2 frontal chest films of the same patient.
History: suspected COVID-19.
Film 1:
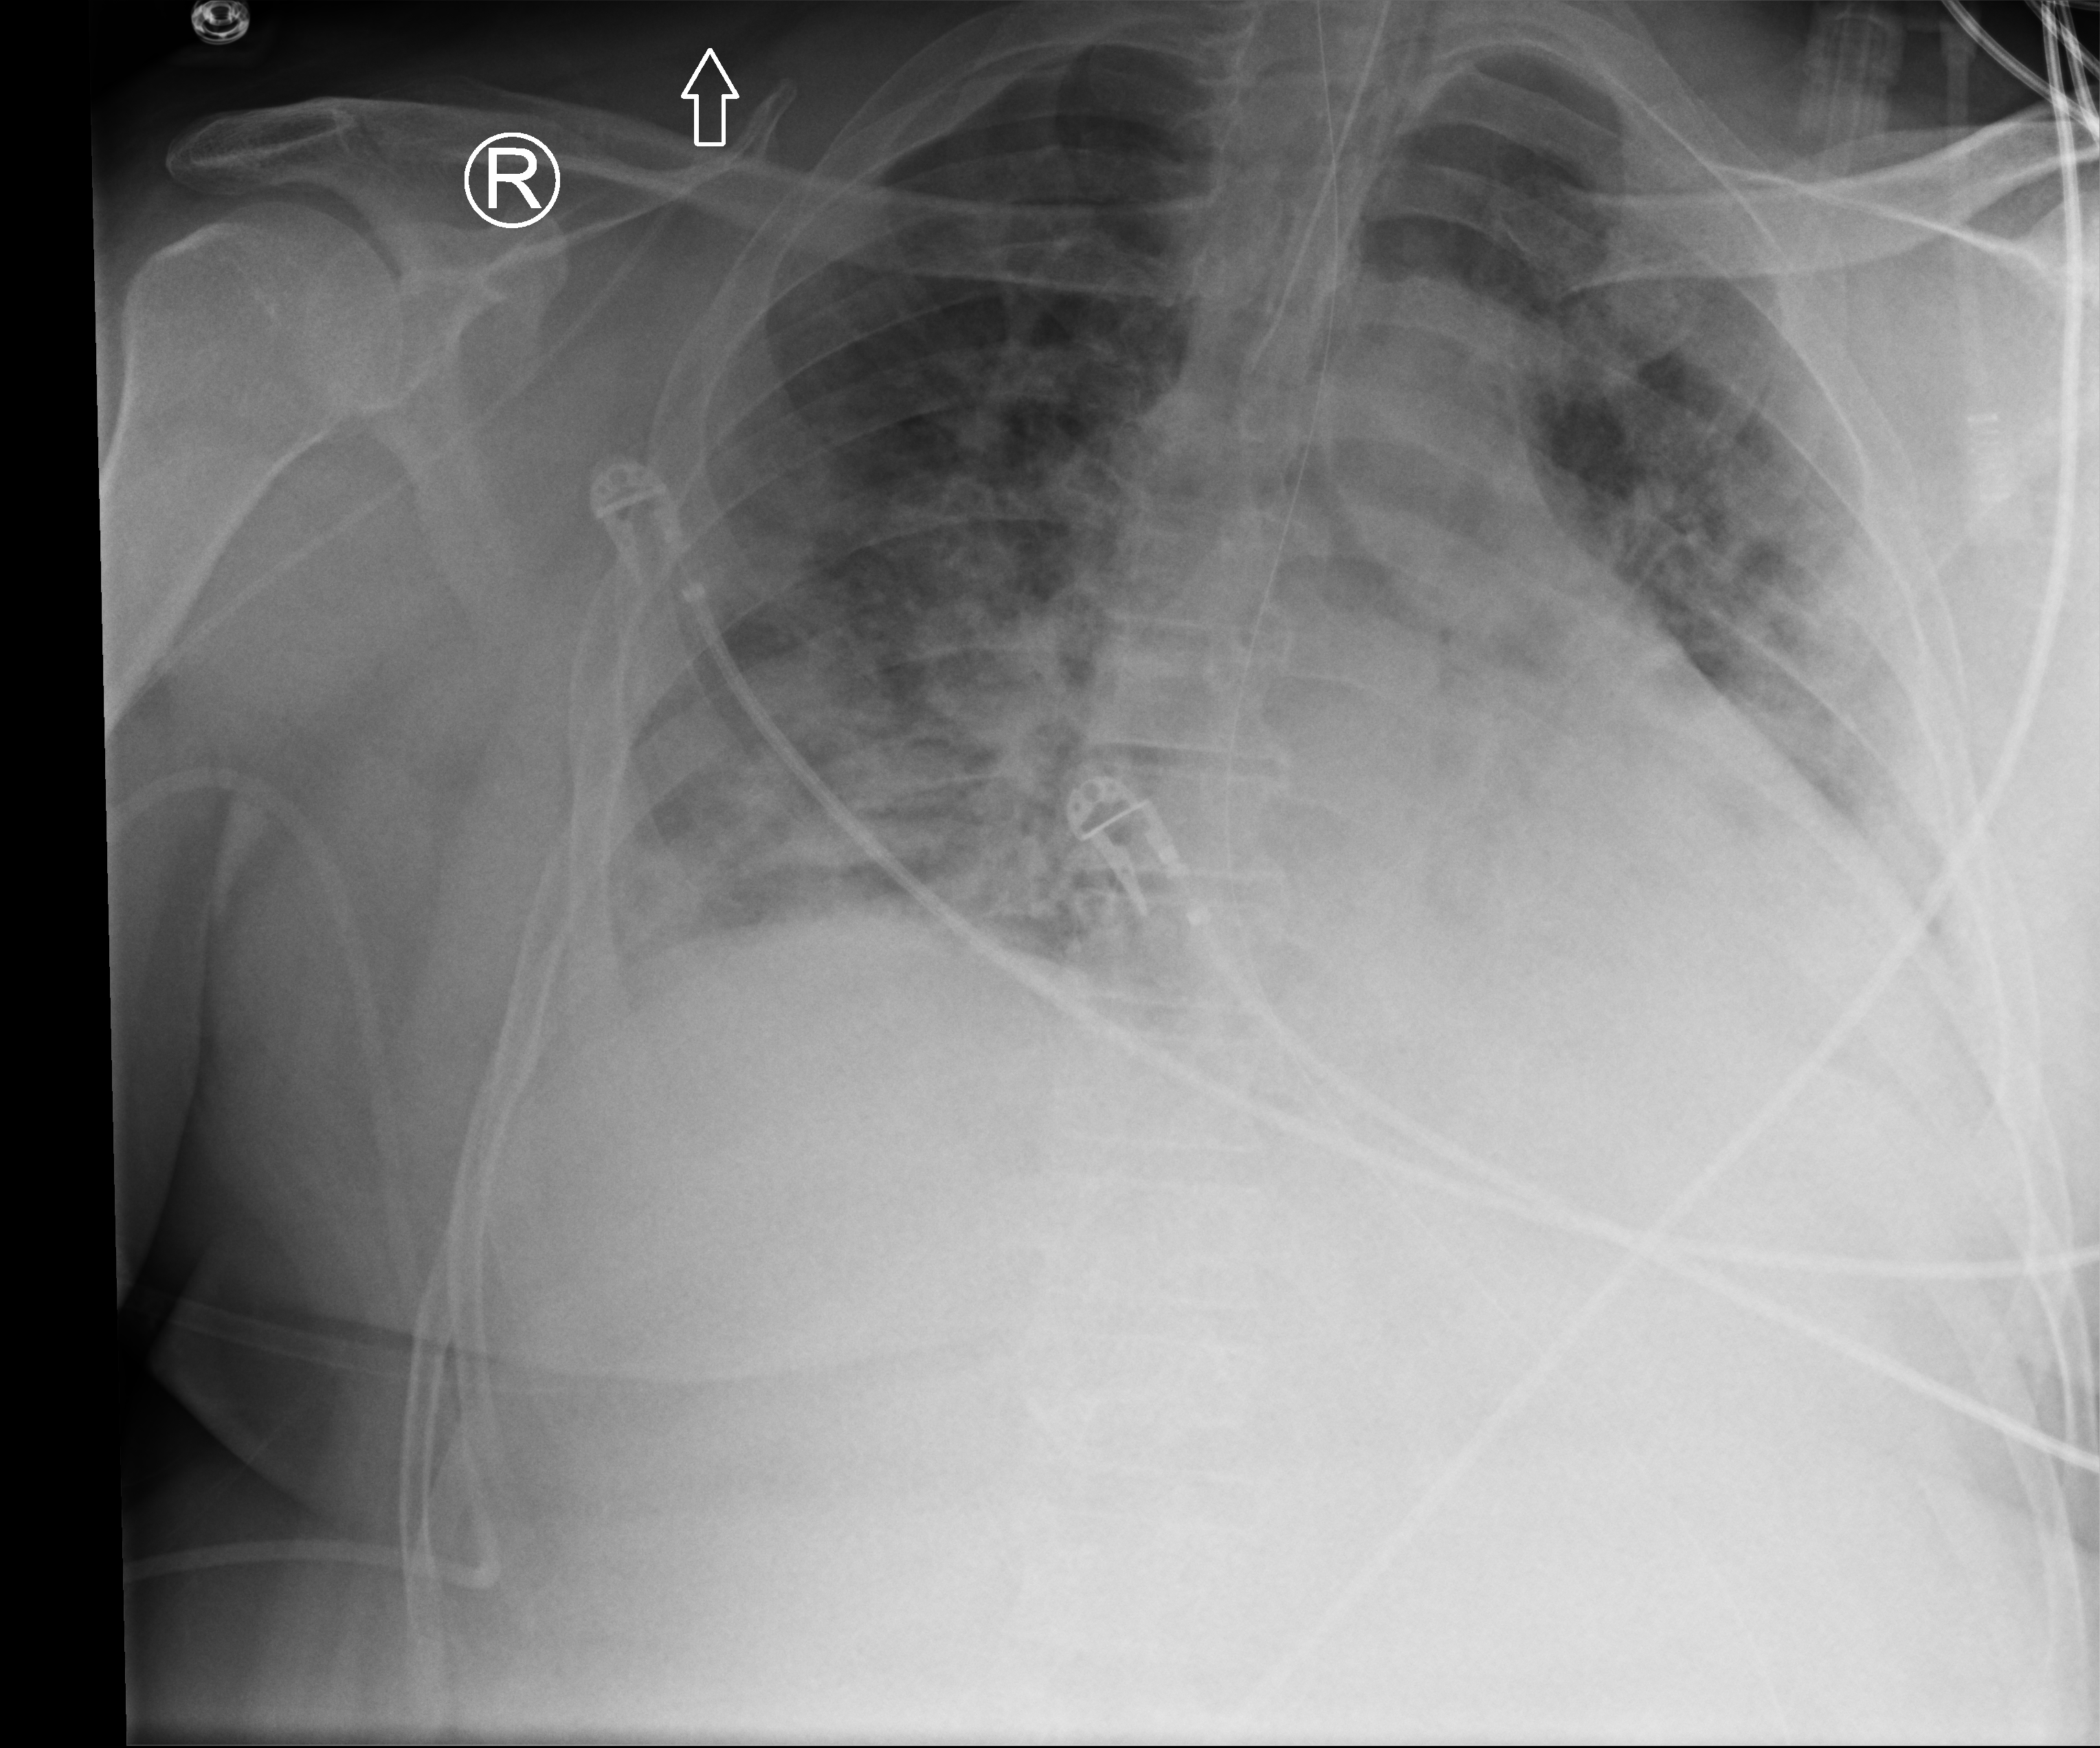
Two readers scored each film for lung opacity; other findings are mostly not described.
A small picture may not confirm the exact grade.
Right lung: mixed opacity, mostly ground-glass, involving 51–100% (readers differ). Left lung: mixed opacity, mostly ground-glass, involving 51–100% (readers differ).
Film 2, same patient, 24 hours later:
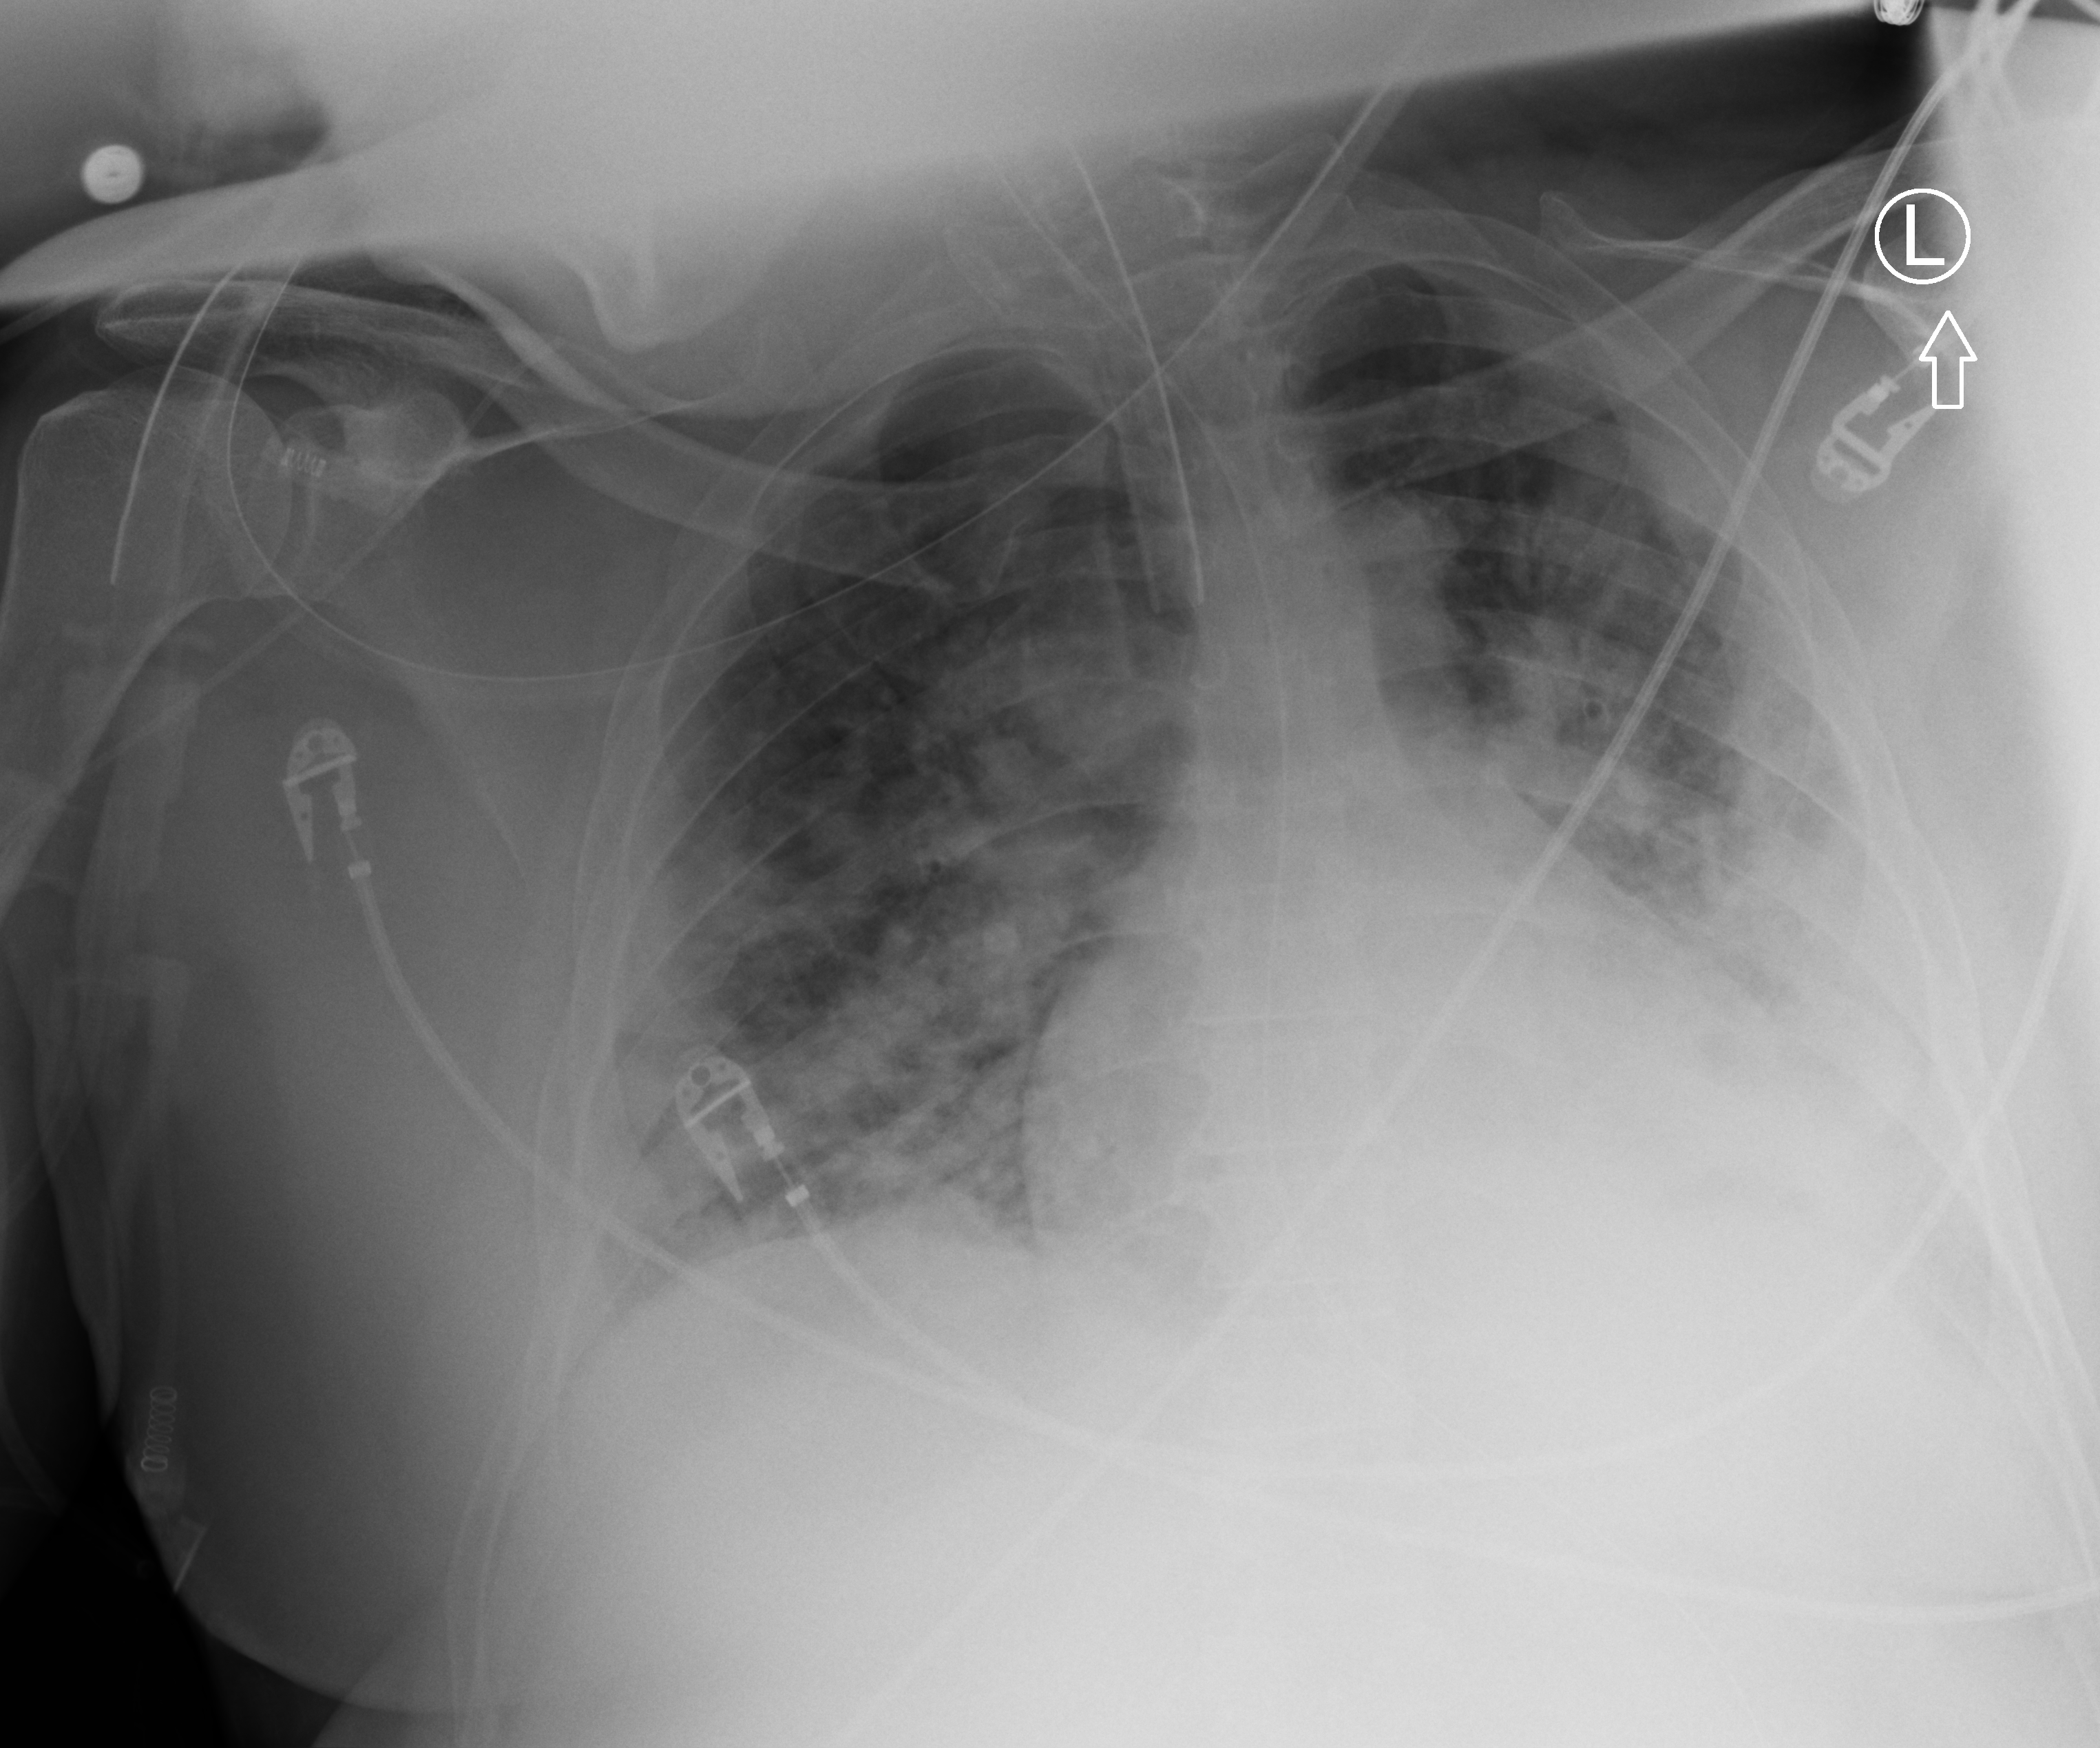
Right lung: mixed opacity, mostly ground-glass, involving 51–100% (readers differ). Left lung: mixed opacity, mostly consolidation, involving 51–100% (readers differ).
Mean total extent is 7 of 8 on both the first and the last film.